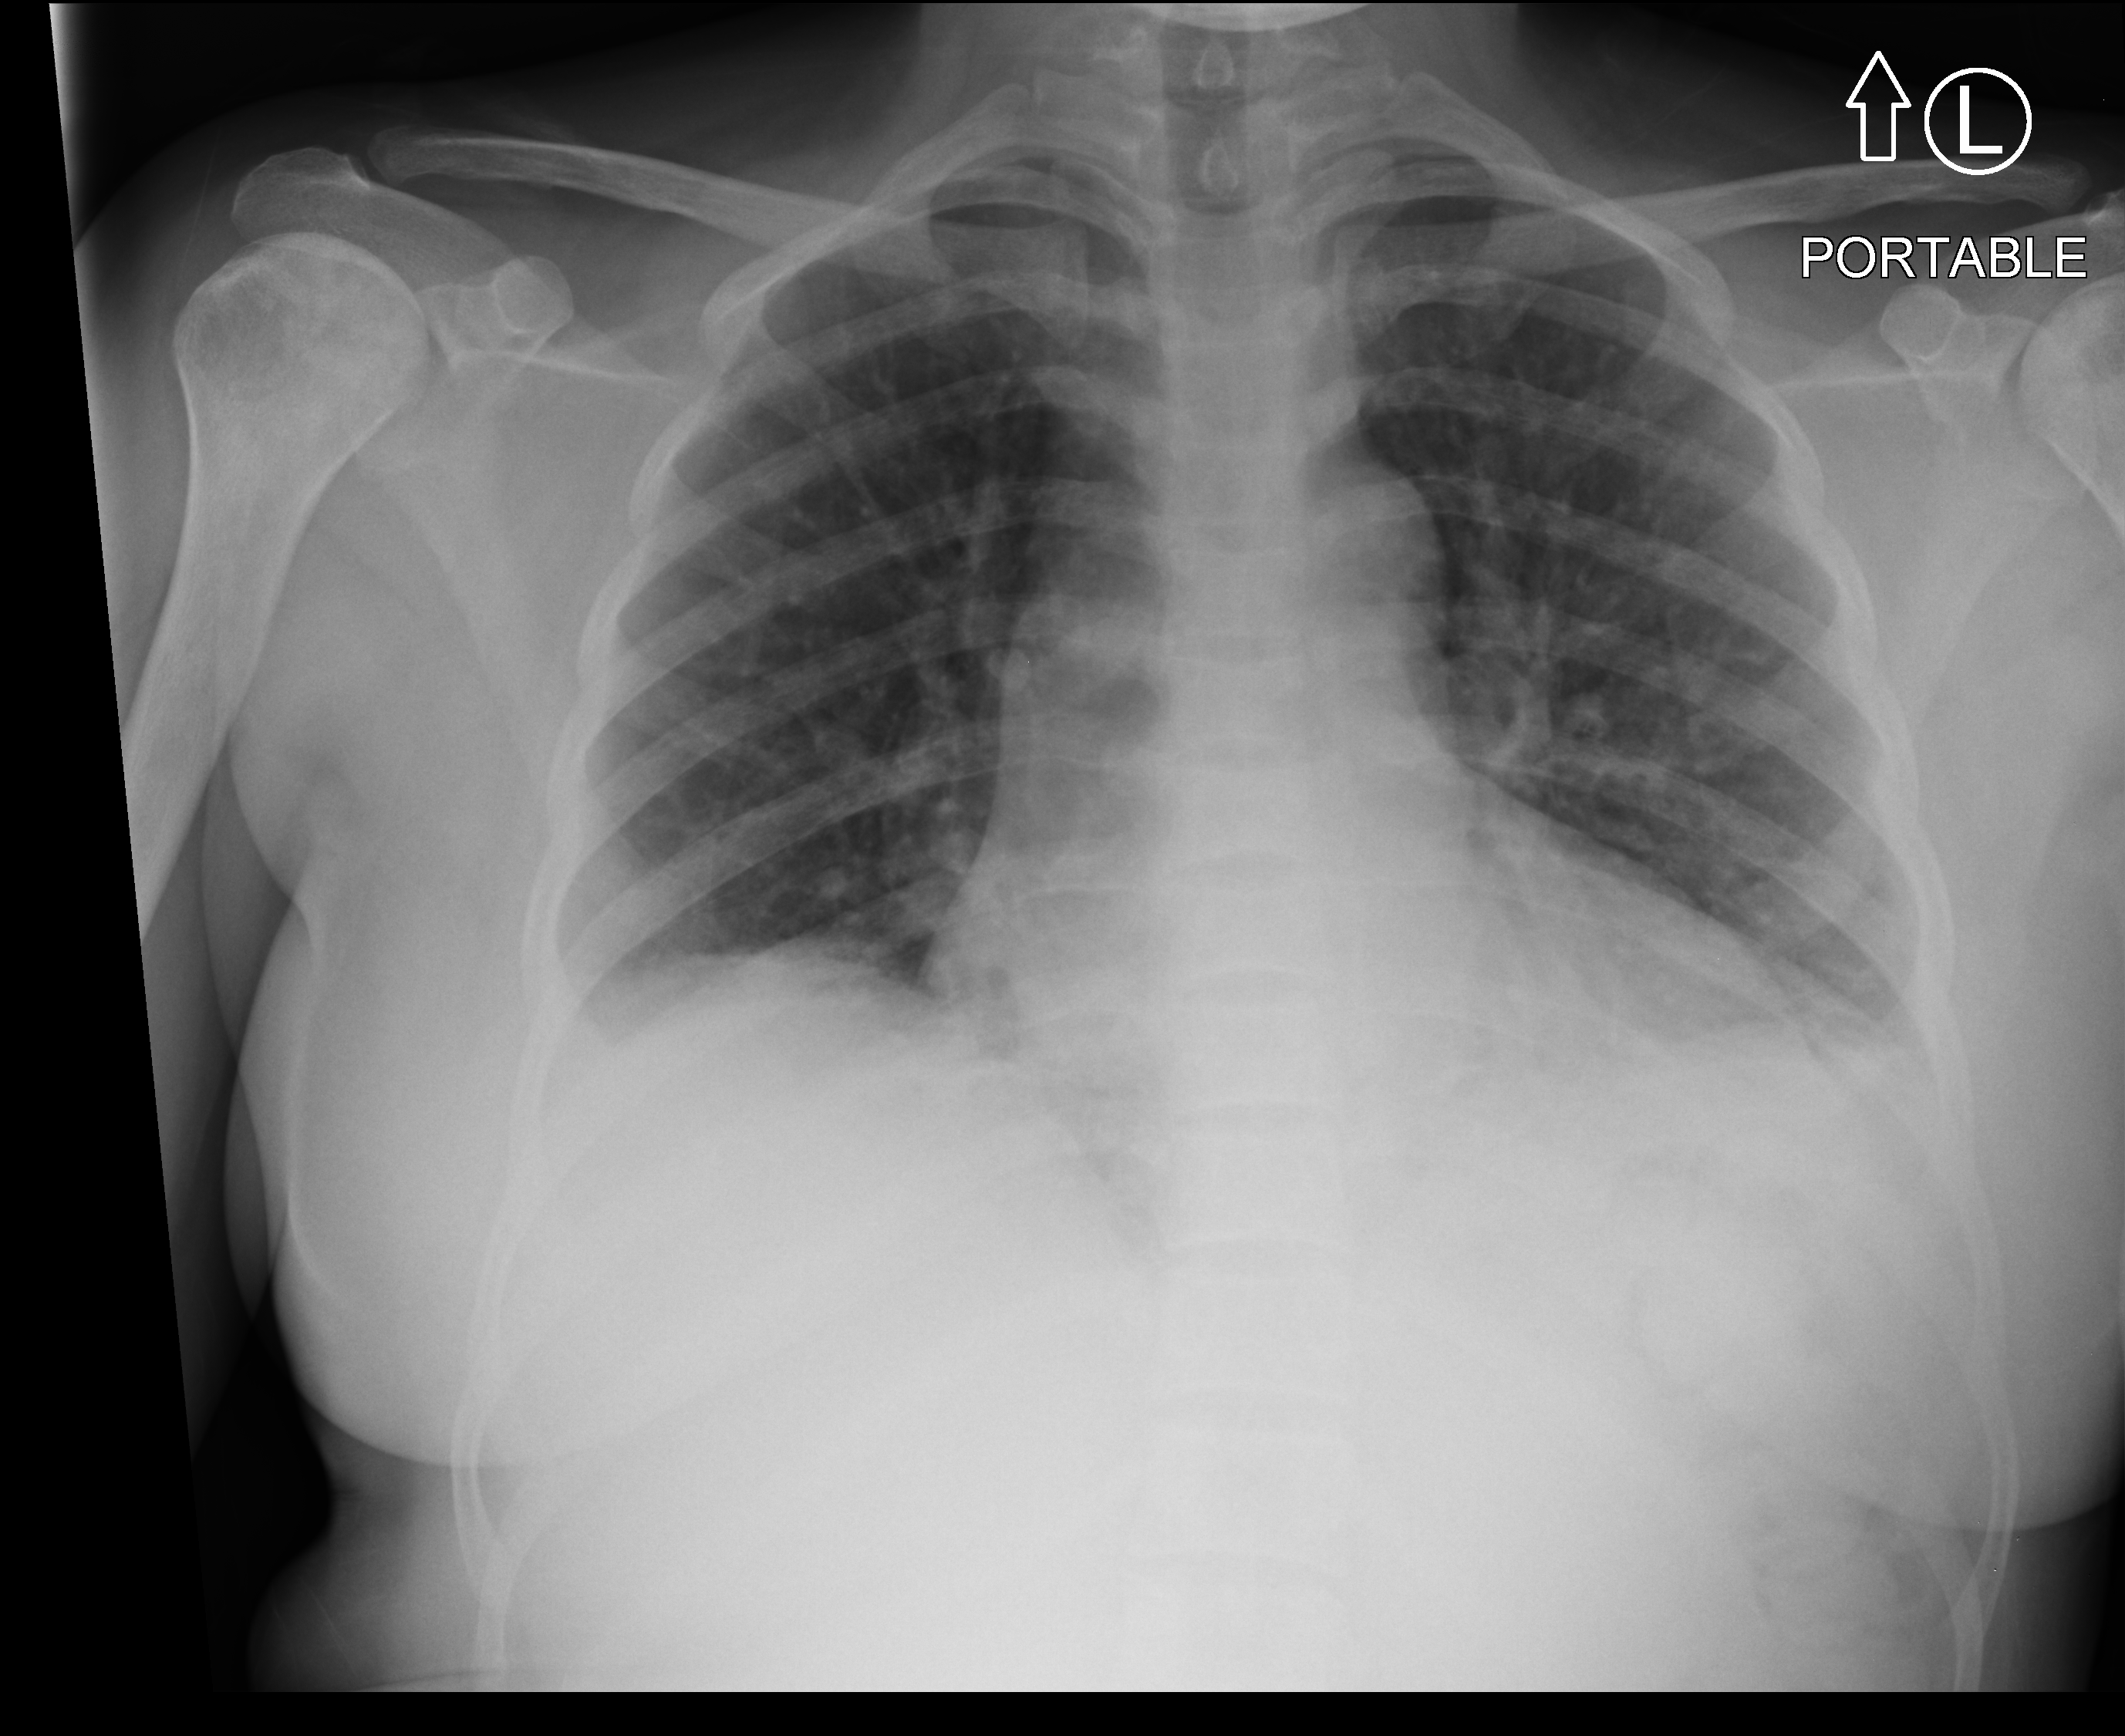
Frontal chest radiograph.
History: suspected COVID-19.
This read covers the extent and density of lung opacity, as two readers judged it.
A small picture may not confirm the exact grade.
Right lung: one reader saw mixed opacity, mostly ground-glass, involving under 25%; the other saw ground-glass opacity, involving under 25%. Left lung: one reader saw mixed opacity, mostly ground-glass, involving 25–50%; the other saw ground-glass opacity, involving under 25%.